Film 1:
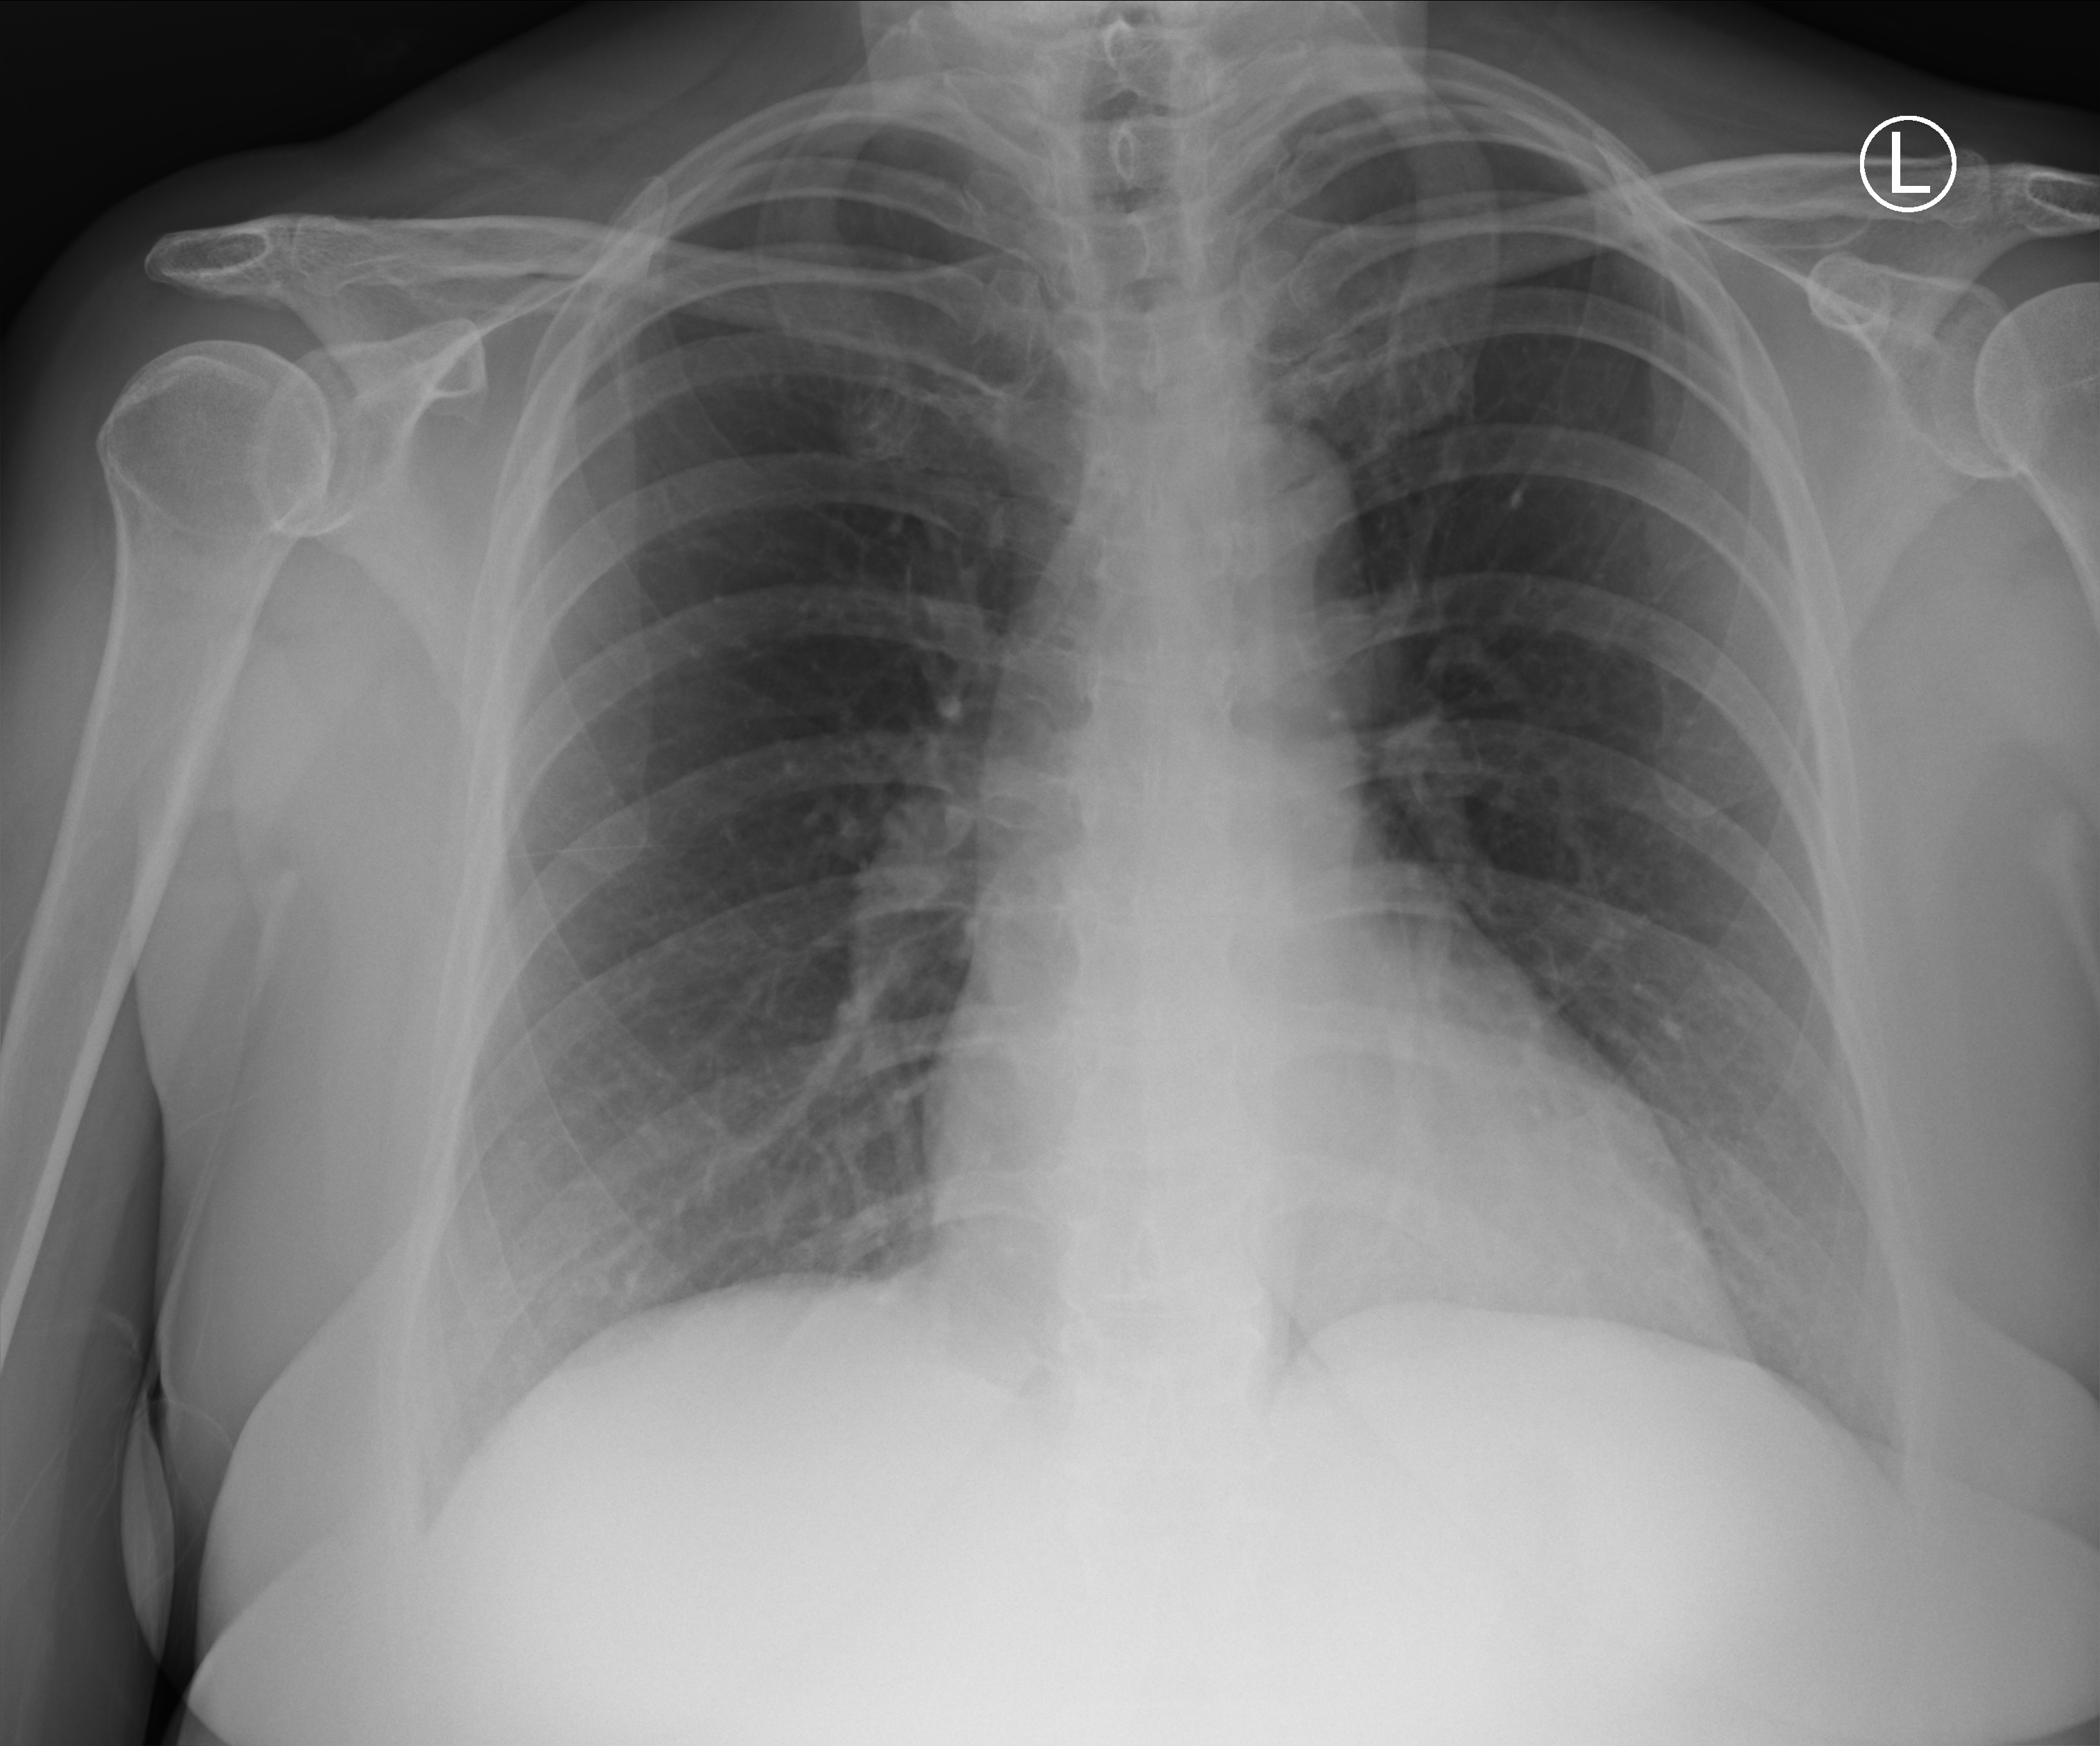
Frontal chest radiograph.
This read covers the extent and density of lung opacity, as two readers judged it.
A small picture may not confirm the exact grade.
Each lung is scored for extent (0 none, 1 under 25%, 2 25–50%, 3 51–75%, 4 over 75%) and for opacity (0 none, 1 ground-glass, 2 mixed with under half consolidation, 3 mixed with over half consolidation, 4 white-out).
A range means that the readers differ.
Right lung extent 0, opacity 0; left lung extent 0, opacity 0. Mean totals: extent 0 of 8, opacity 0 of 8.
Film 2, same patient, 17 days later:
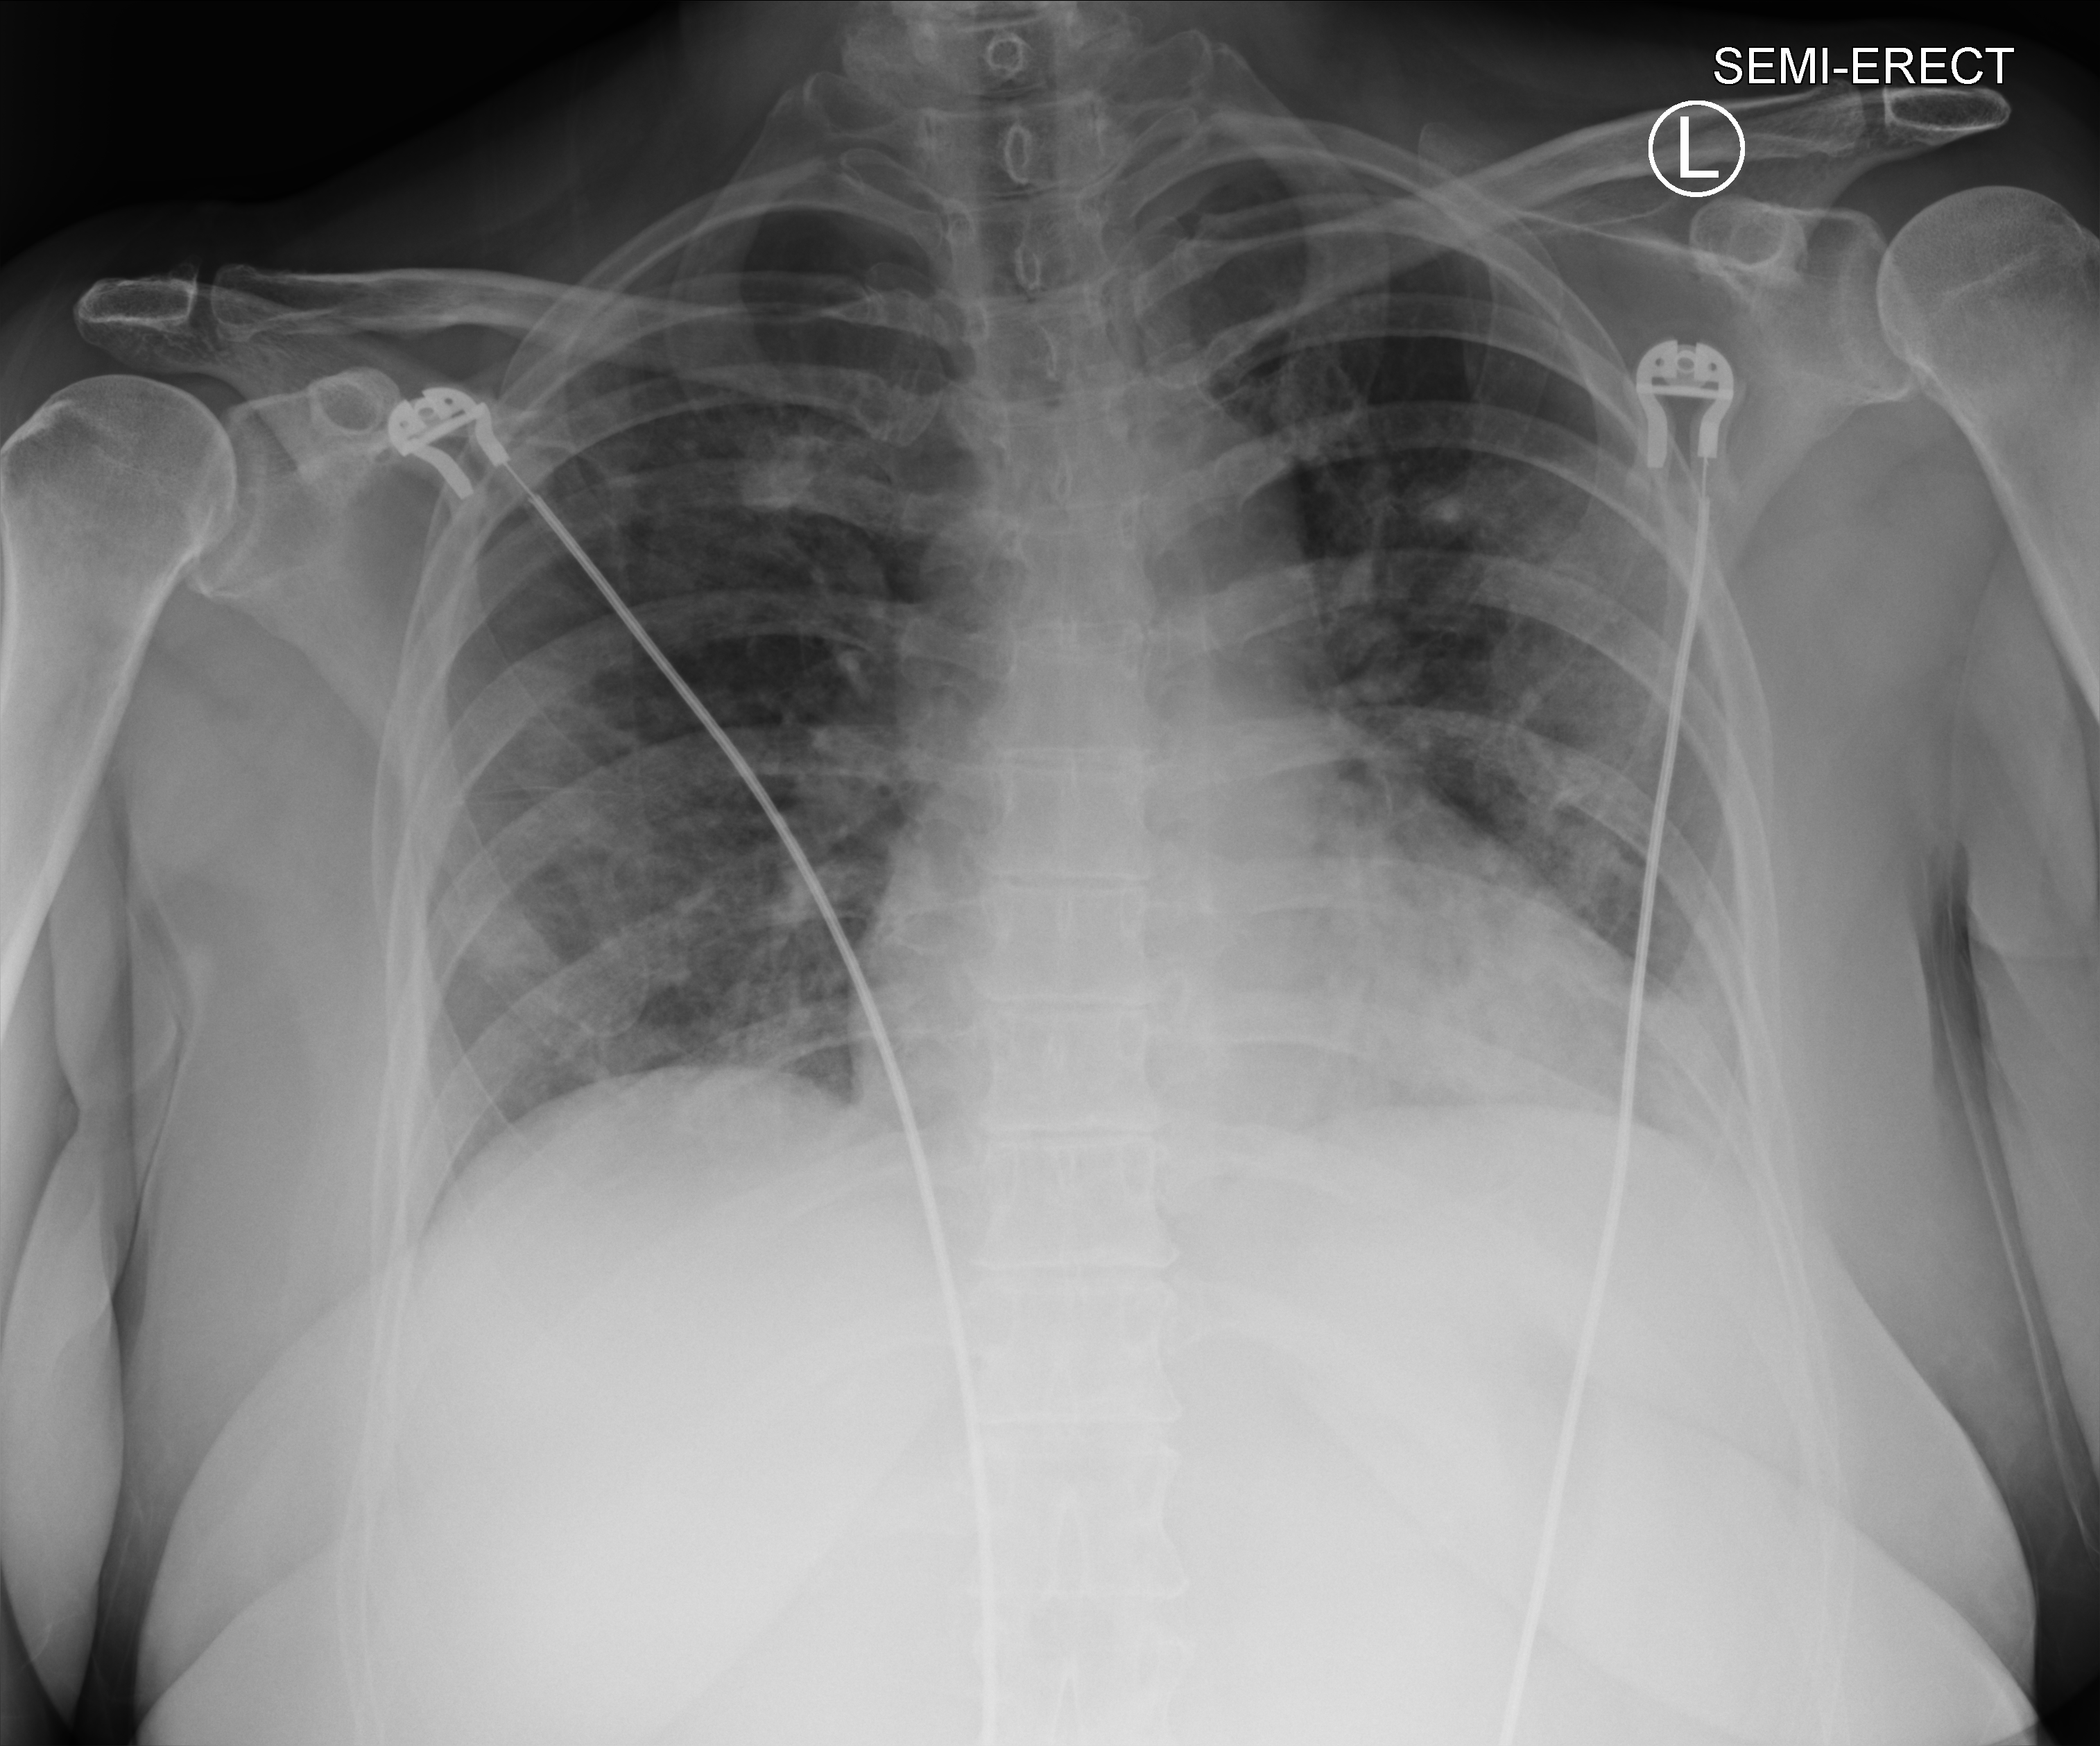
Right lung extent 1–2, opacity 1; left lung extent 2–3, opacity 2–3. Mean totals: extent 4 of 8, opacity 3.5 of 8.
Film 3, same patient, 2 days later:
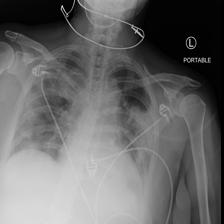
Right lung extent 3–4, opacity 2–3; left lung extent 3, opacity 3. Mean totals: extent 6.5 of 8, opacity 5.5 of 8.
Mean total extent rose from 0 of 8 on the first film to 6.5 on the last.